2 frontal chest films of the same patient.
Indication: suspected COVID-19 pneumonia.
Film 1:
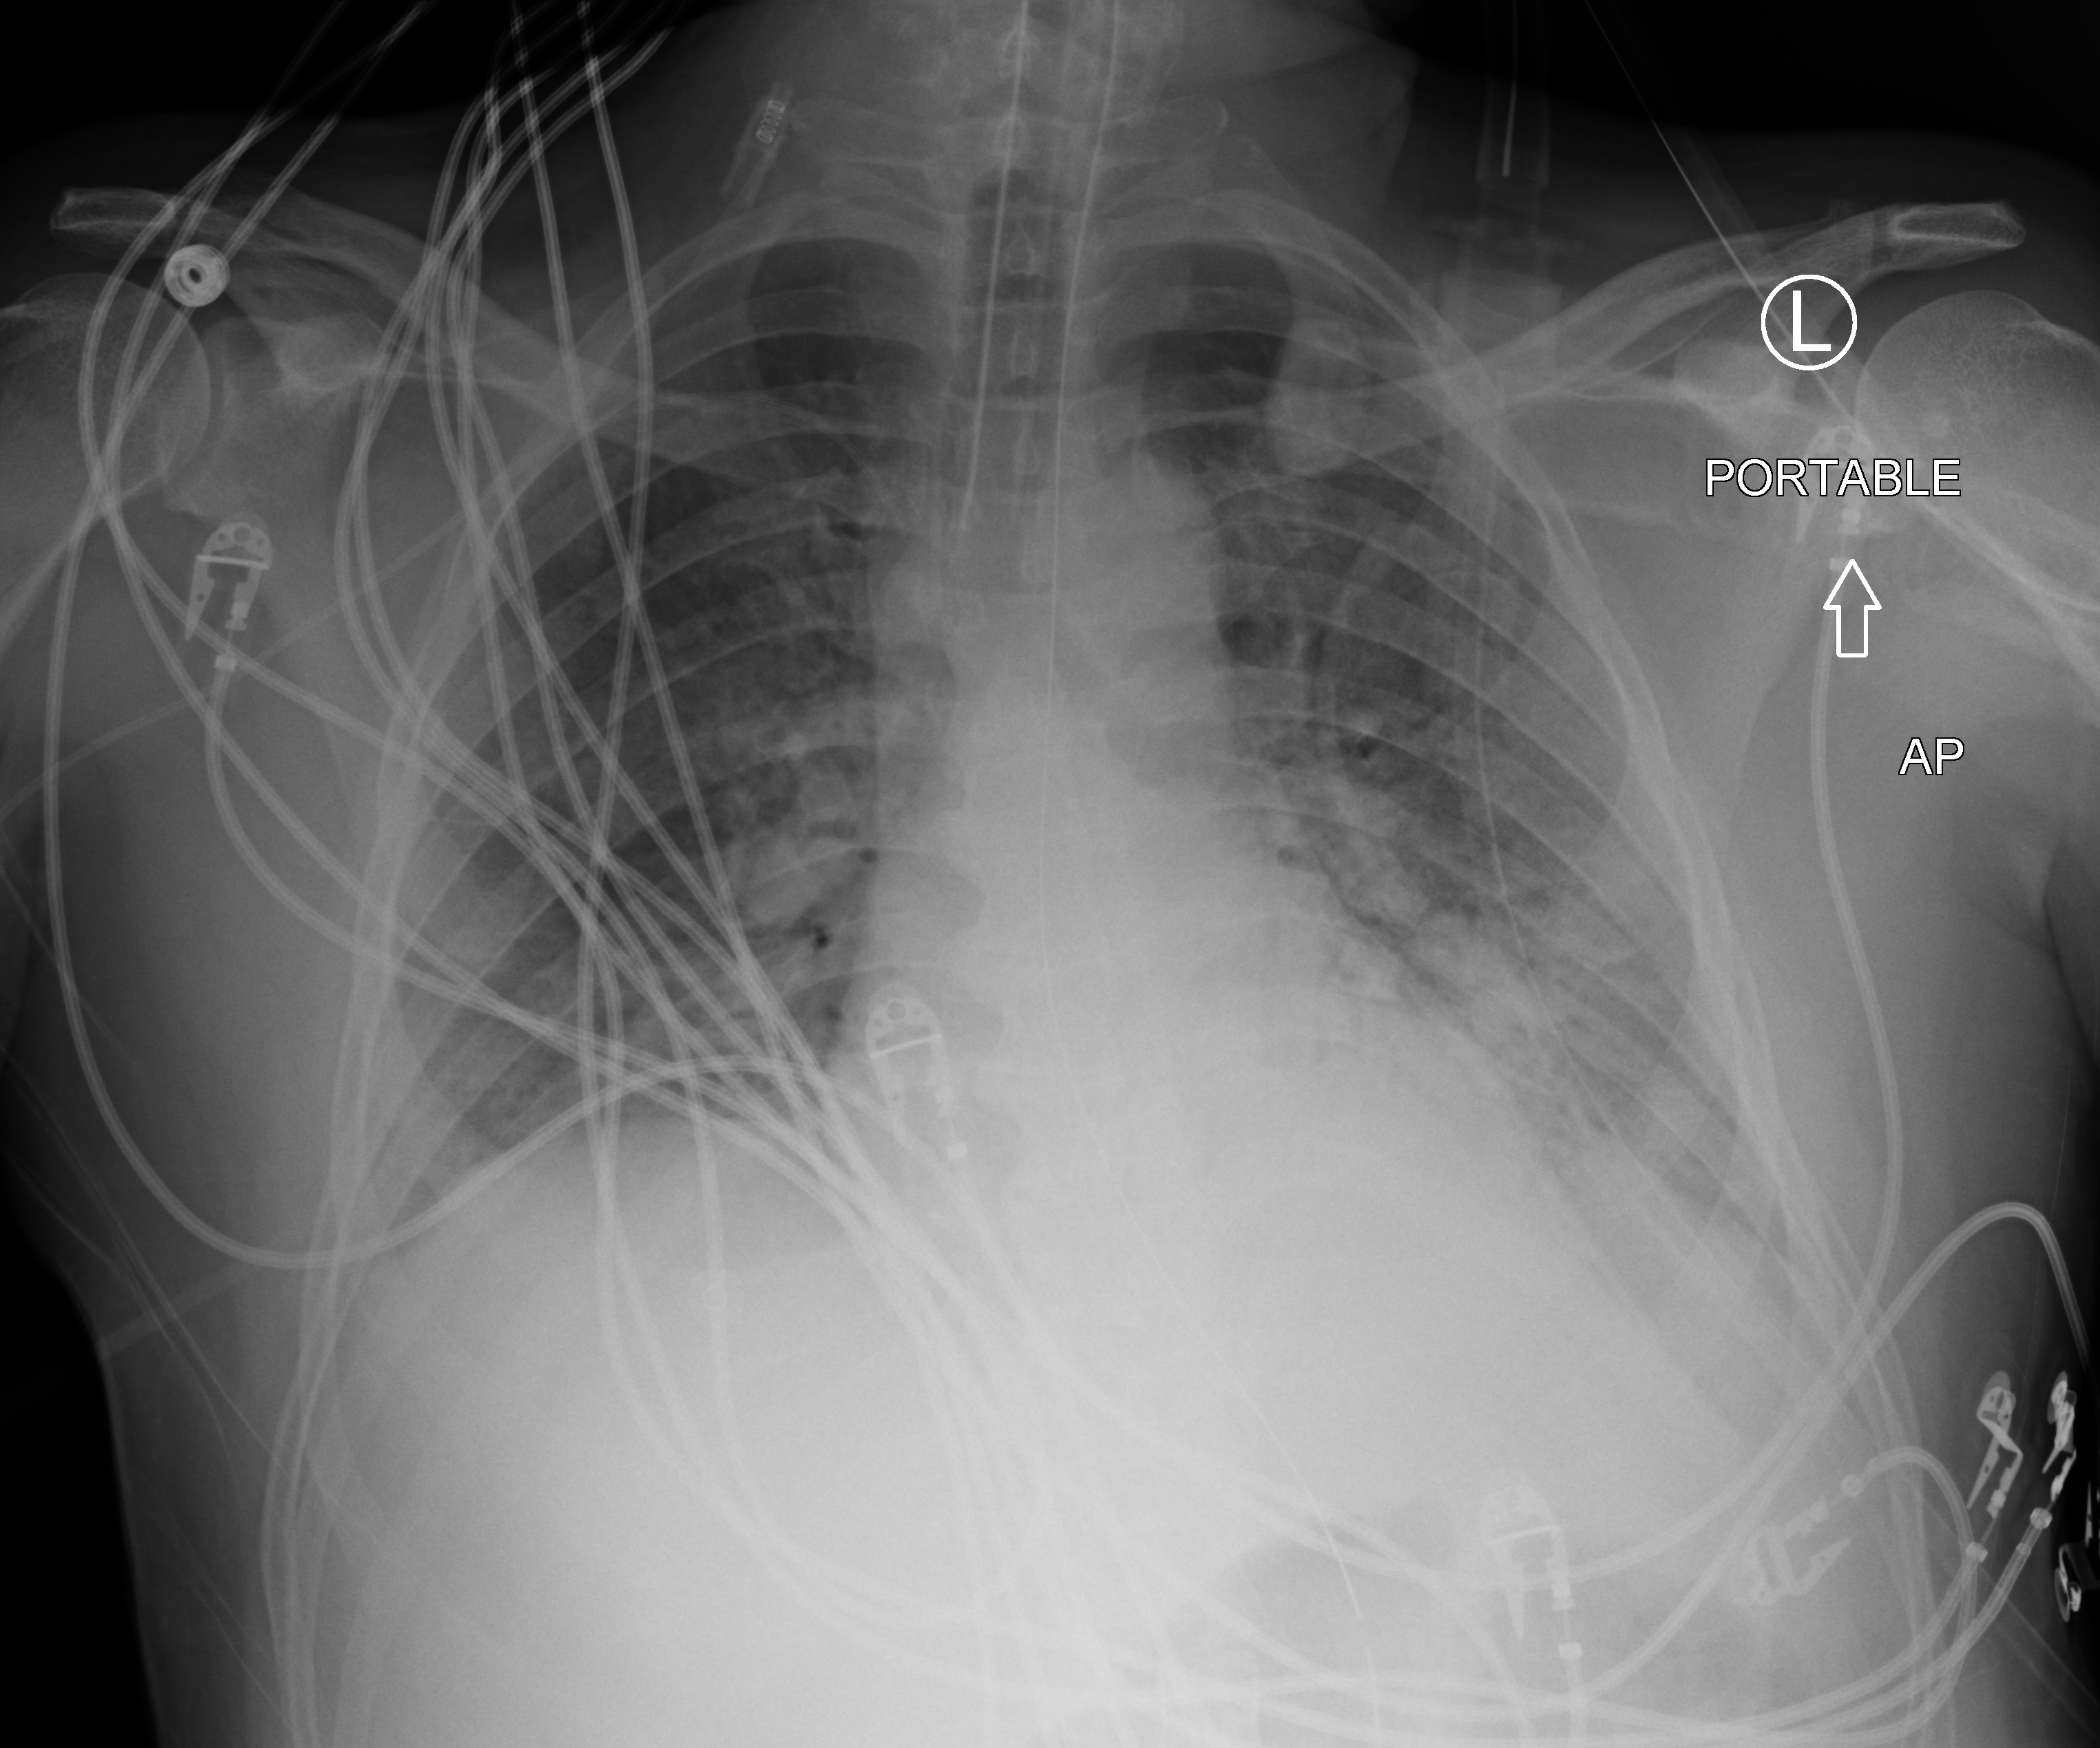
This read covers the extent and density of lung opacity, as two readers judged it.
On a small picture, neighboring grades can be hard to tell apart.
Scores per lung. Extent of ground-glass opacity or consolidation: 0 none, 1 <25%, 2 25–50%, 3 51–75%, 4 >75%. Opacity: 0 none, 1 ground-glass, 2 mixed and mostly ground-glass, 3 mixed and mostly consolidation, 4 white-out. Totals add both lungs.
Reader 1: extent right 3, left 3 (total 6); opacity right 2, left 3 (total 5).
Reader 2: extent right 3, left 4 (total 7); opacity right 2, left 2 (total 4).
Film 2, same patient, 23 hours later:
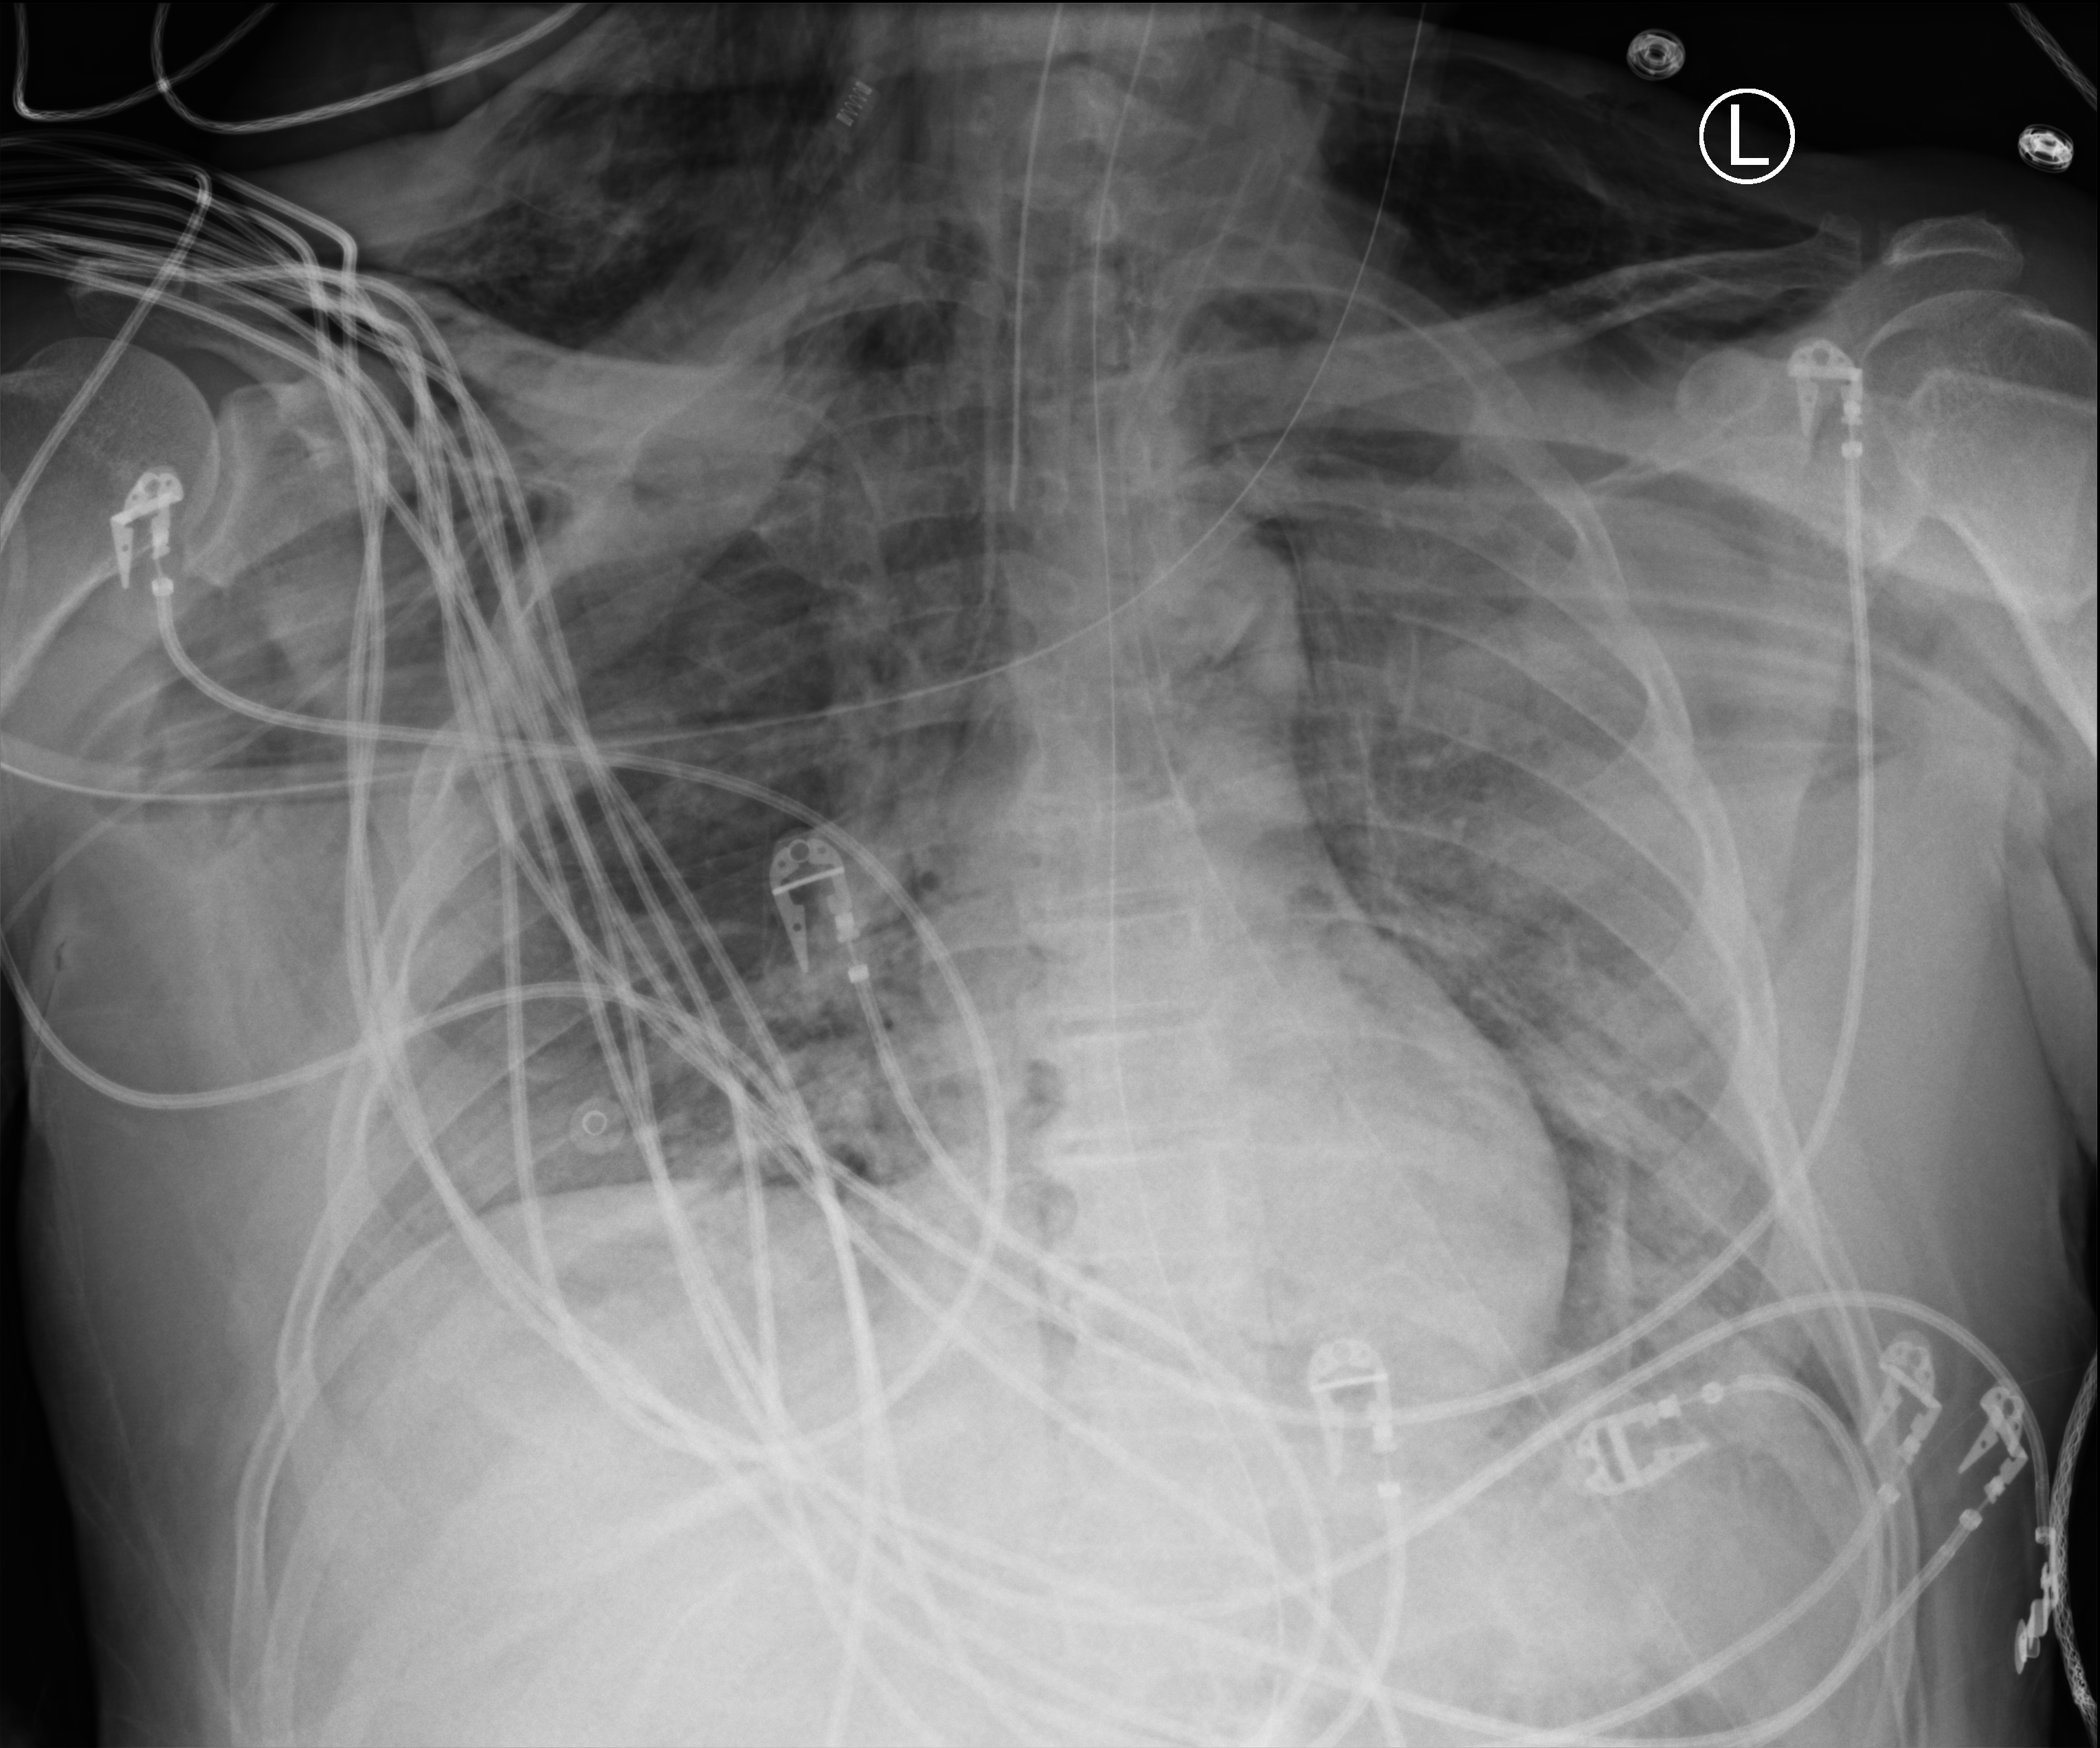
Reader 1: extent right 3, left 3 (total 6); opacity right 2, left 3 (total 5).
Reader 2: extent right 4, left 4 (total 8); opacity right 2, left 2 (total 4).
From the first film to the last, mean total extent rose from 6.5 to 7 of 8.